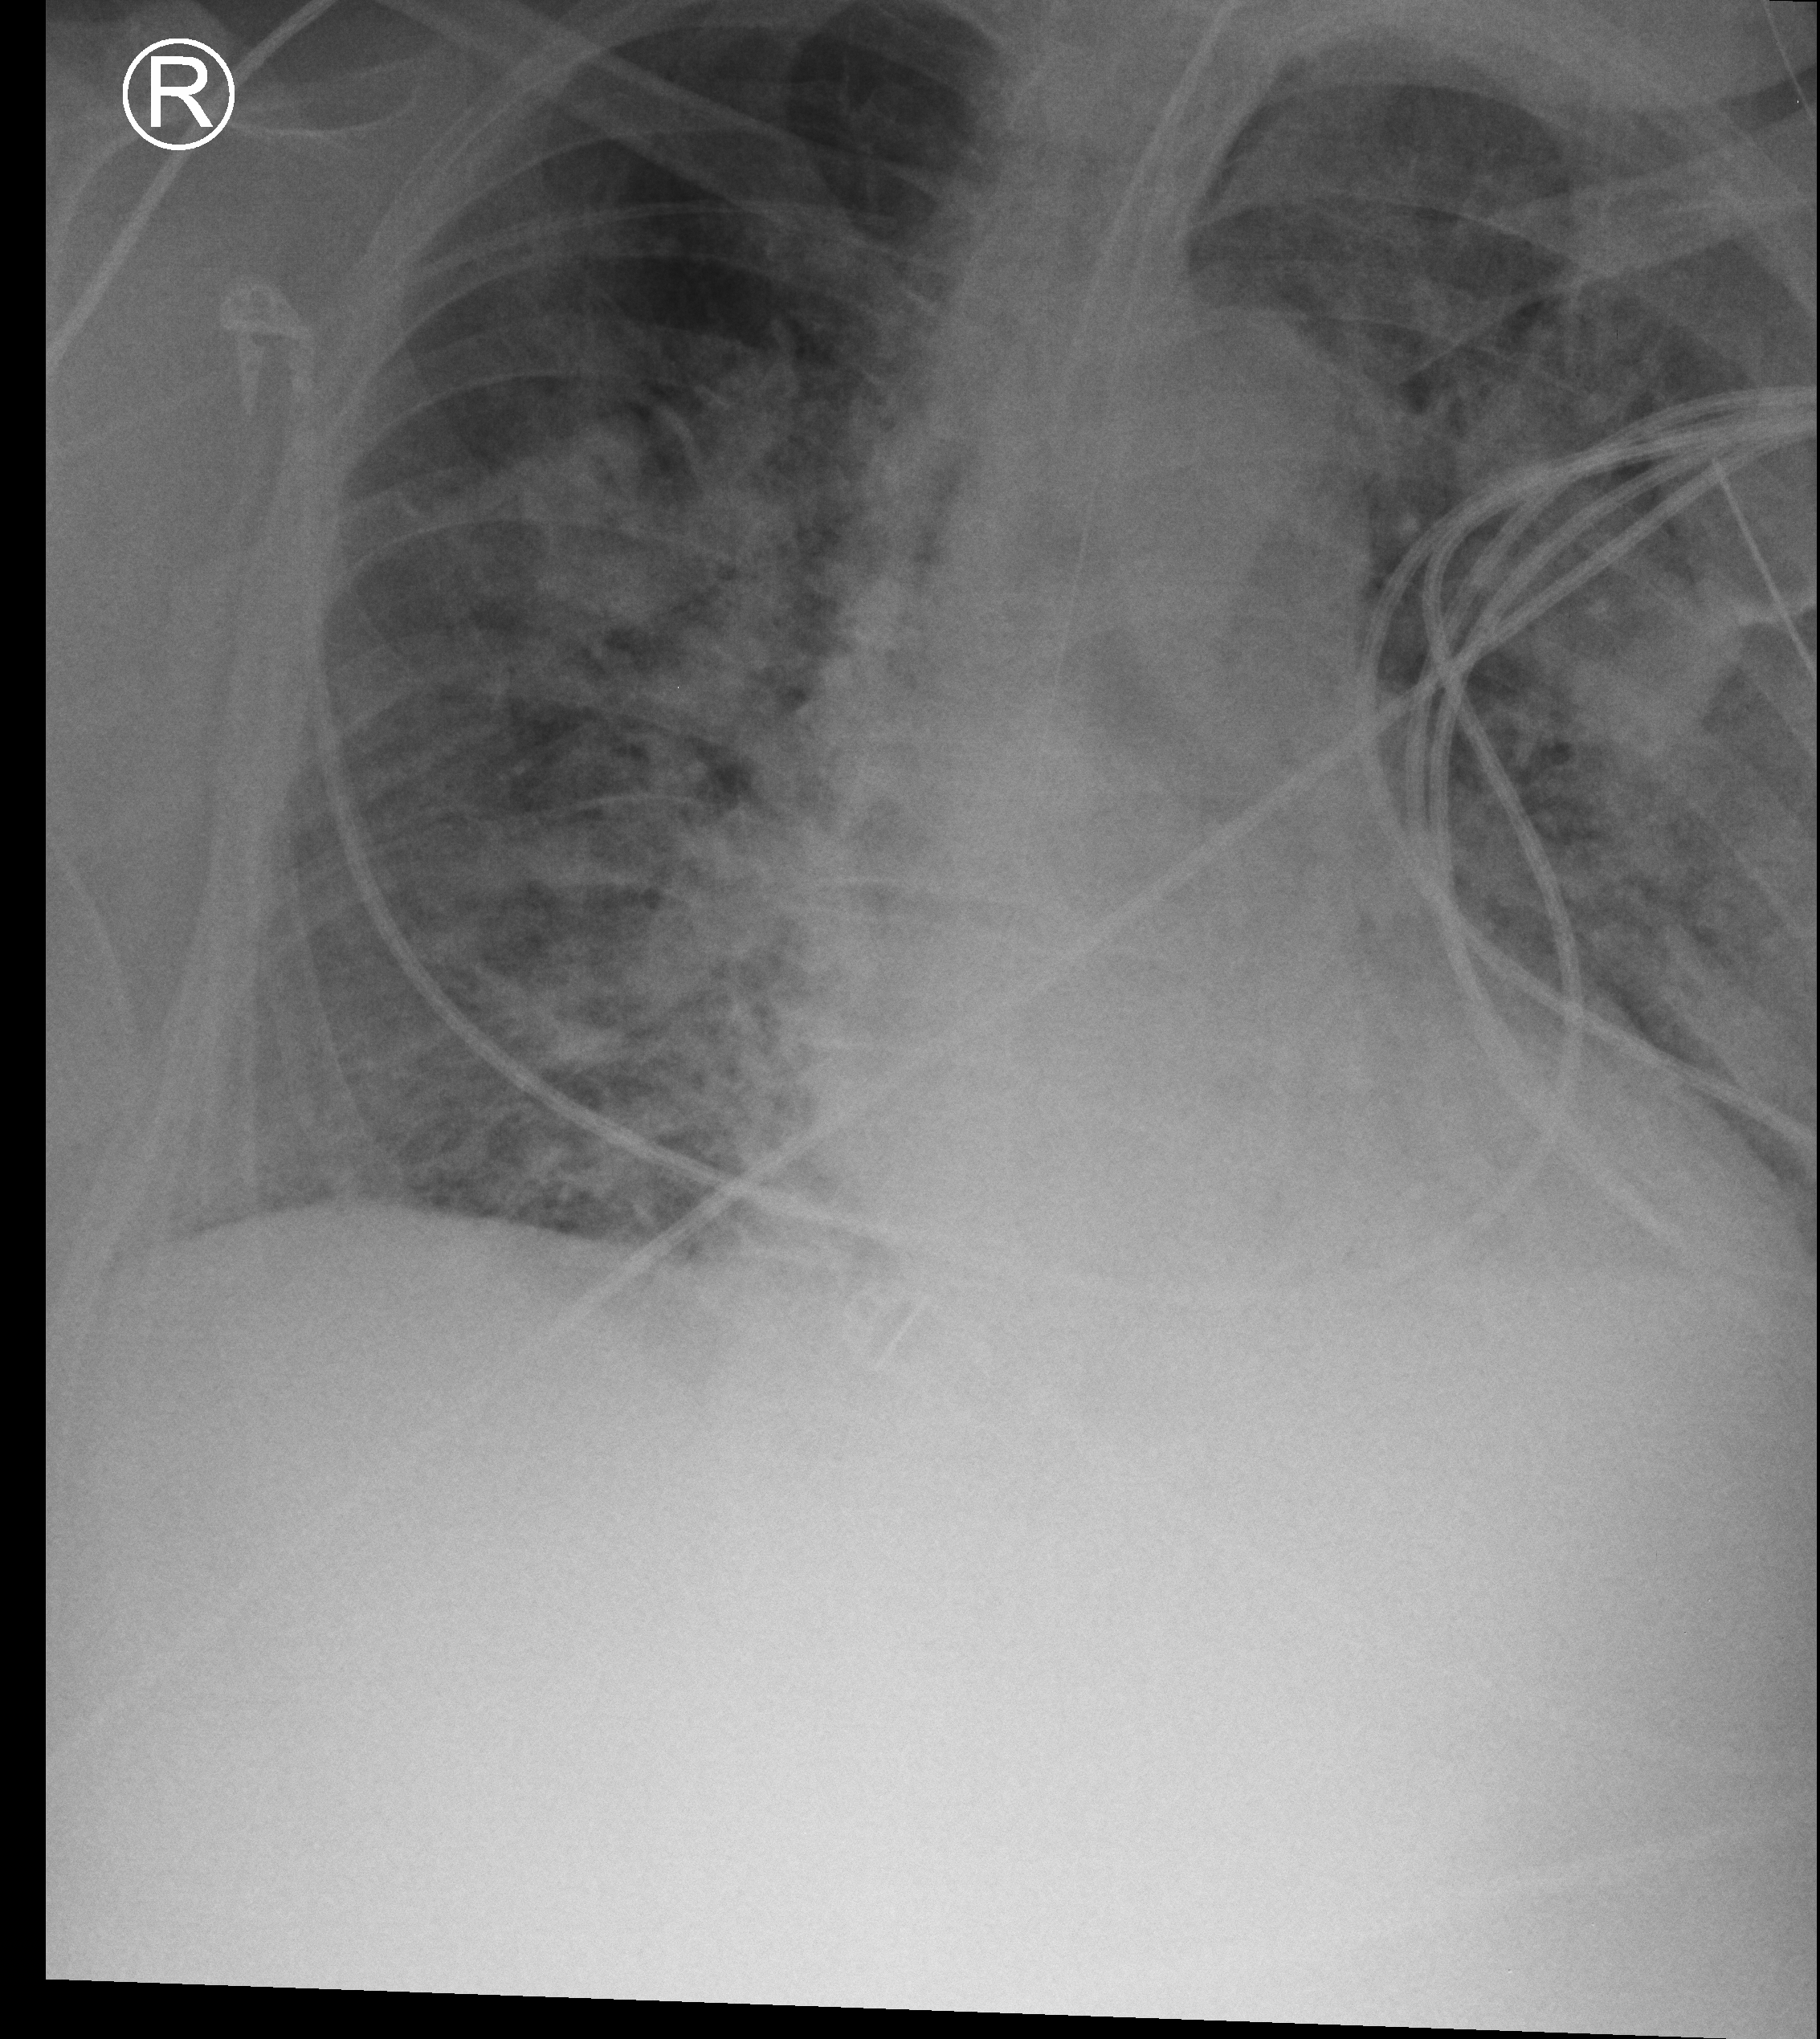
Frontal chest radiograph.
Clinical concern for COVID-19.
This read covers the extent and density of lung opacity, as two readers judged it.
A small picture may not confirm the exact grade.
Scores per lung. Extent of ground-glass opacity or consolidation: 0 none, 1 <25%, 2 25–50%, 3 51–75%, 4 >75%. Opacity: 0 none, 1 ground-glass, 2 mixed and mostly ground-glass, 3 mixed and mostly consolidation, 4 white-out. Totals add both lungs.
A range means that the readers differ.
Right lung extent 3, opacity 2–3; left lung extent 3, opacity 2–3. Mean totals: extent 6 of 8, opacity 5 of 8.